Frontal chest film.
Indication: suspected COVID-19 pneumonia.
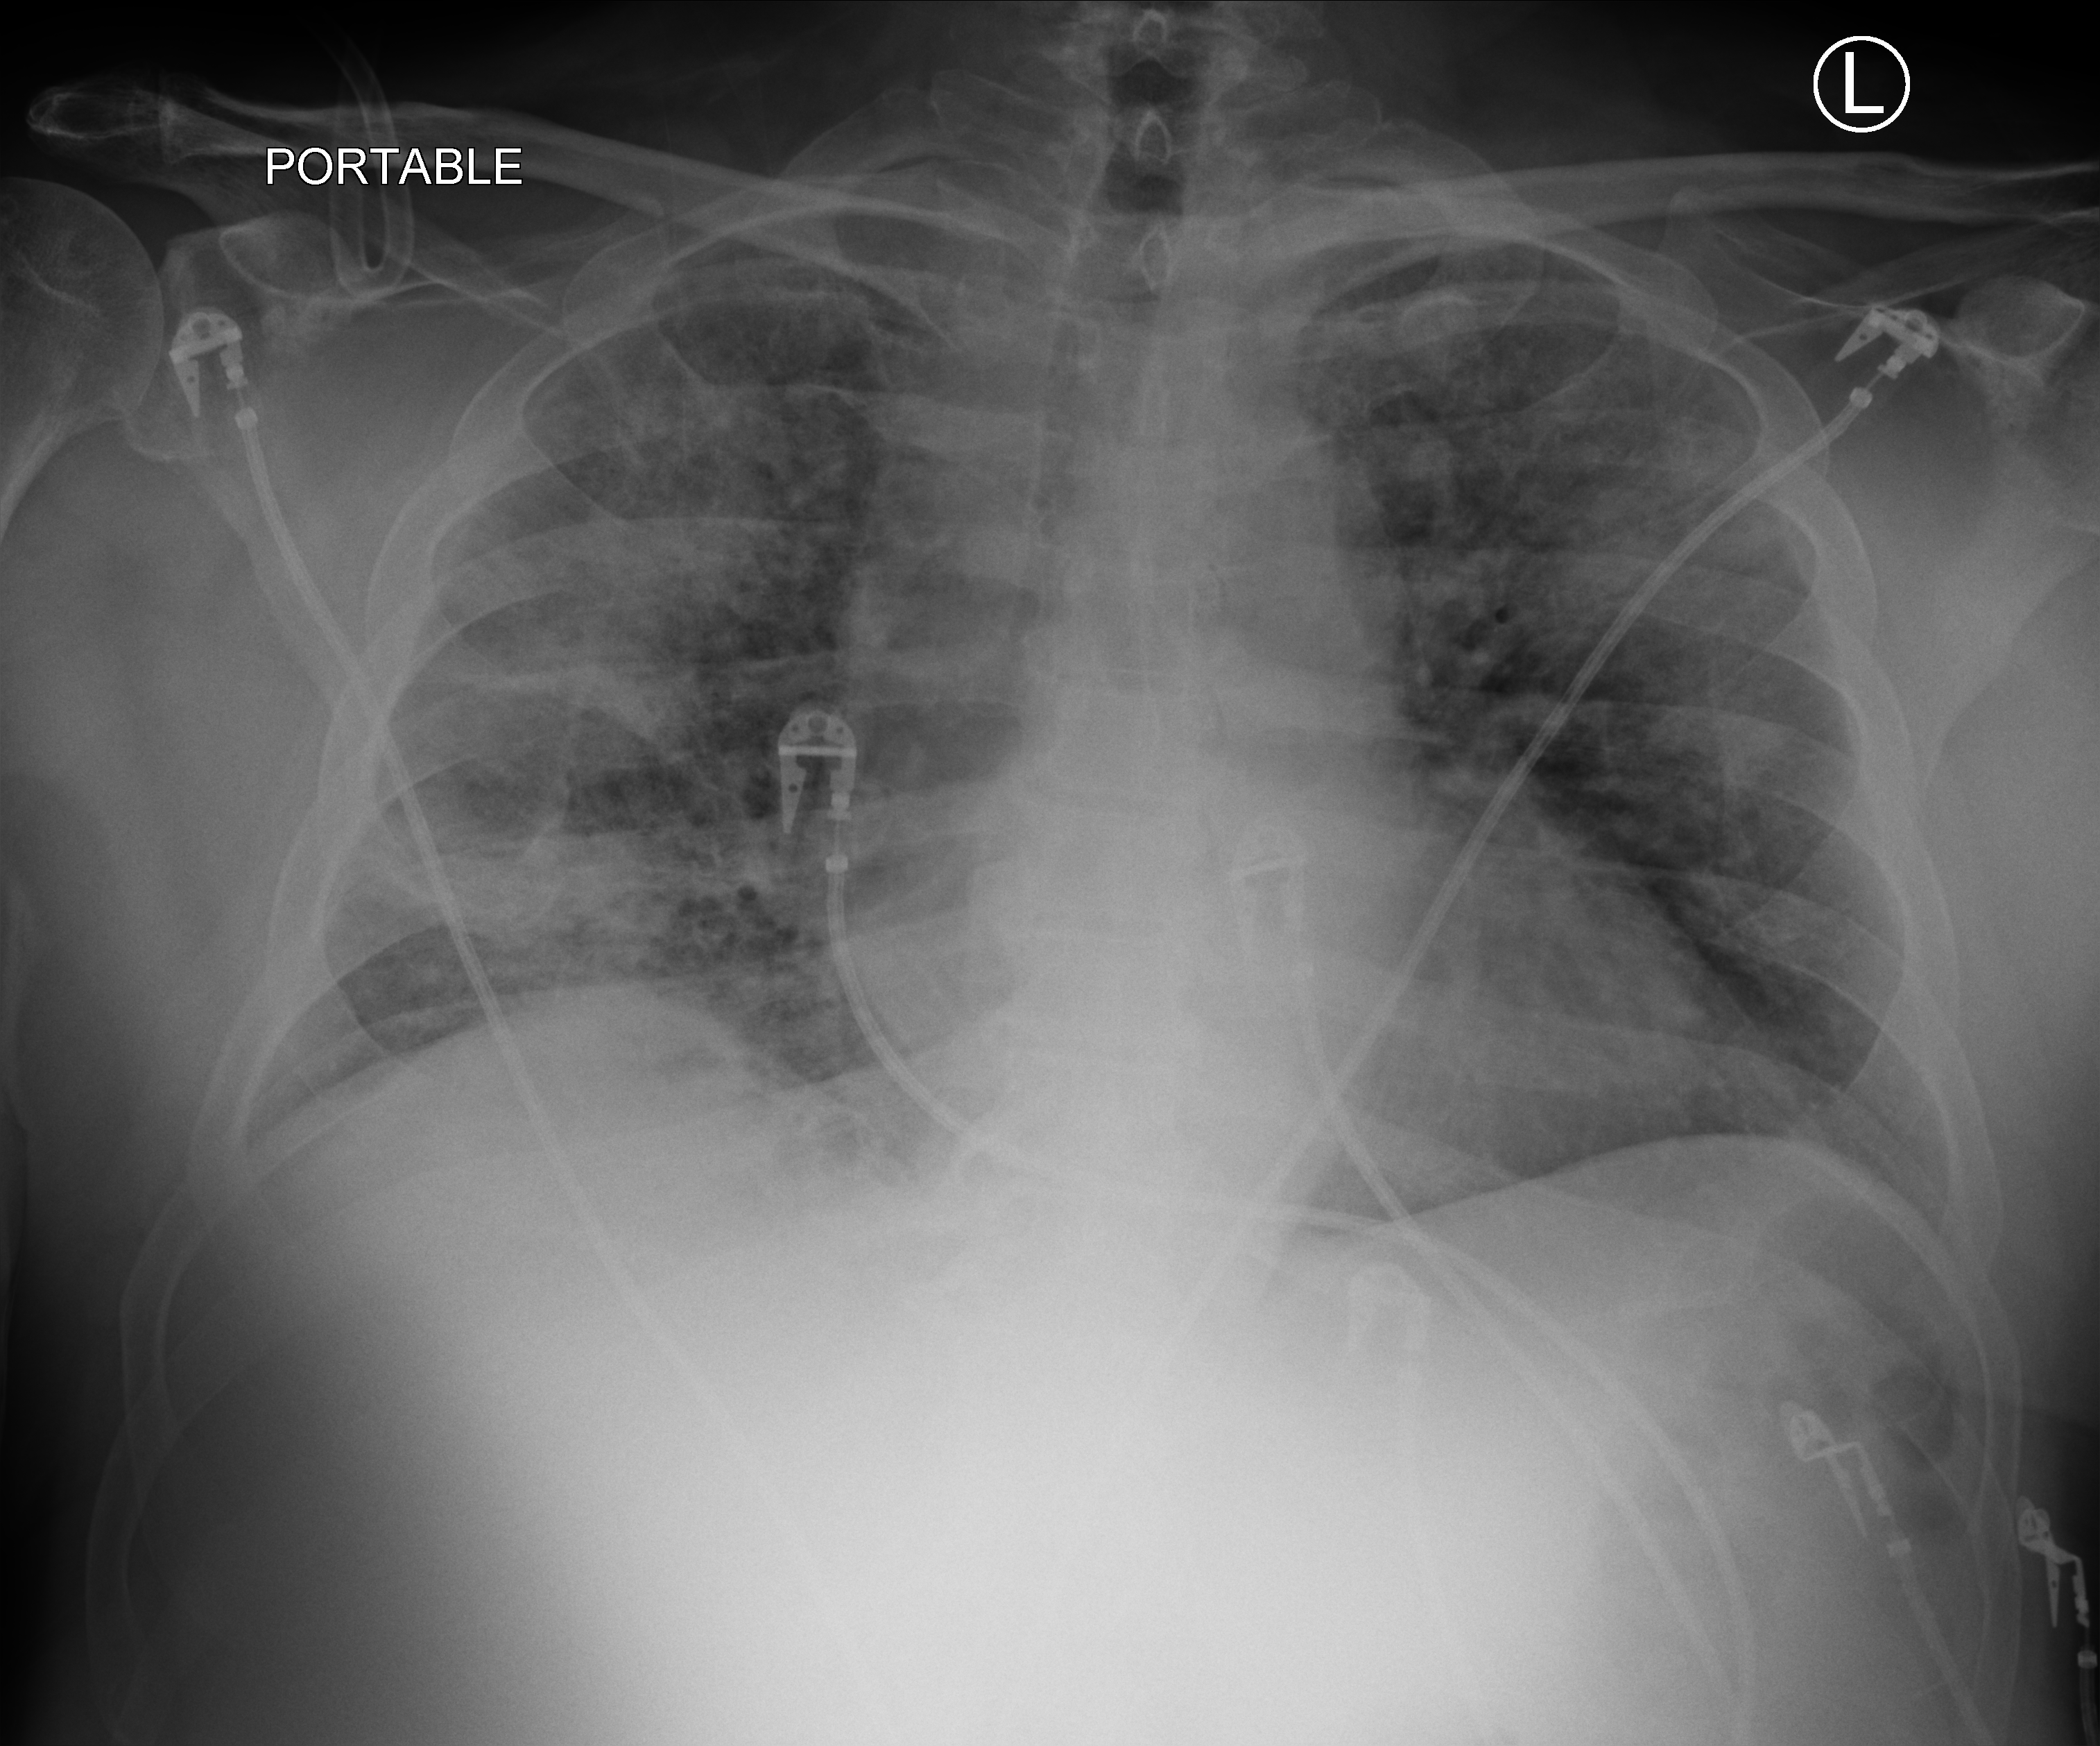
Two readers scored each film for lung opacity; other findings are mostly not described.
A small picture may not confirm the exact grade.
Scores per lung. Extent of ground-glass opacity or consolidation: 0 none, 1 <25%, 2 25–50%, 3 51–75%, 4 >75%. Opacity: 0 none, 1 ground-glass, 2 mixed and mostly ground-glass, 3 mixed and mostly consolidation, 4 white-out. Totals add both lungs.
Reader 1: extent right 4, left 3 (total 7); opacity right 3, left 2 (total 5).
Reader 2: extent right 4, left 4 (total 8); opacity right 3, left 2 (total 5).